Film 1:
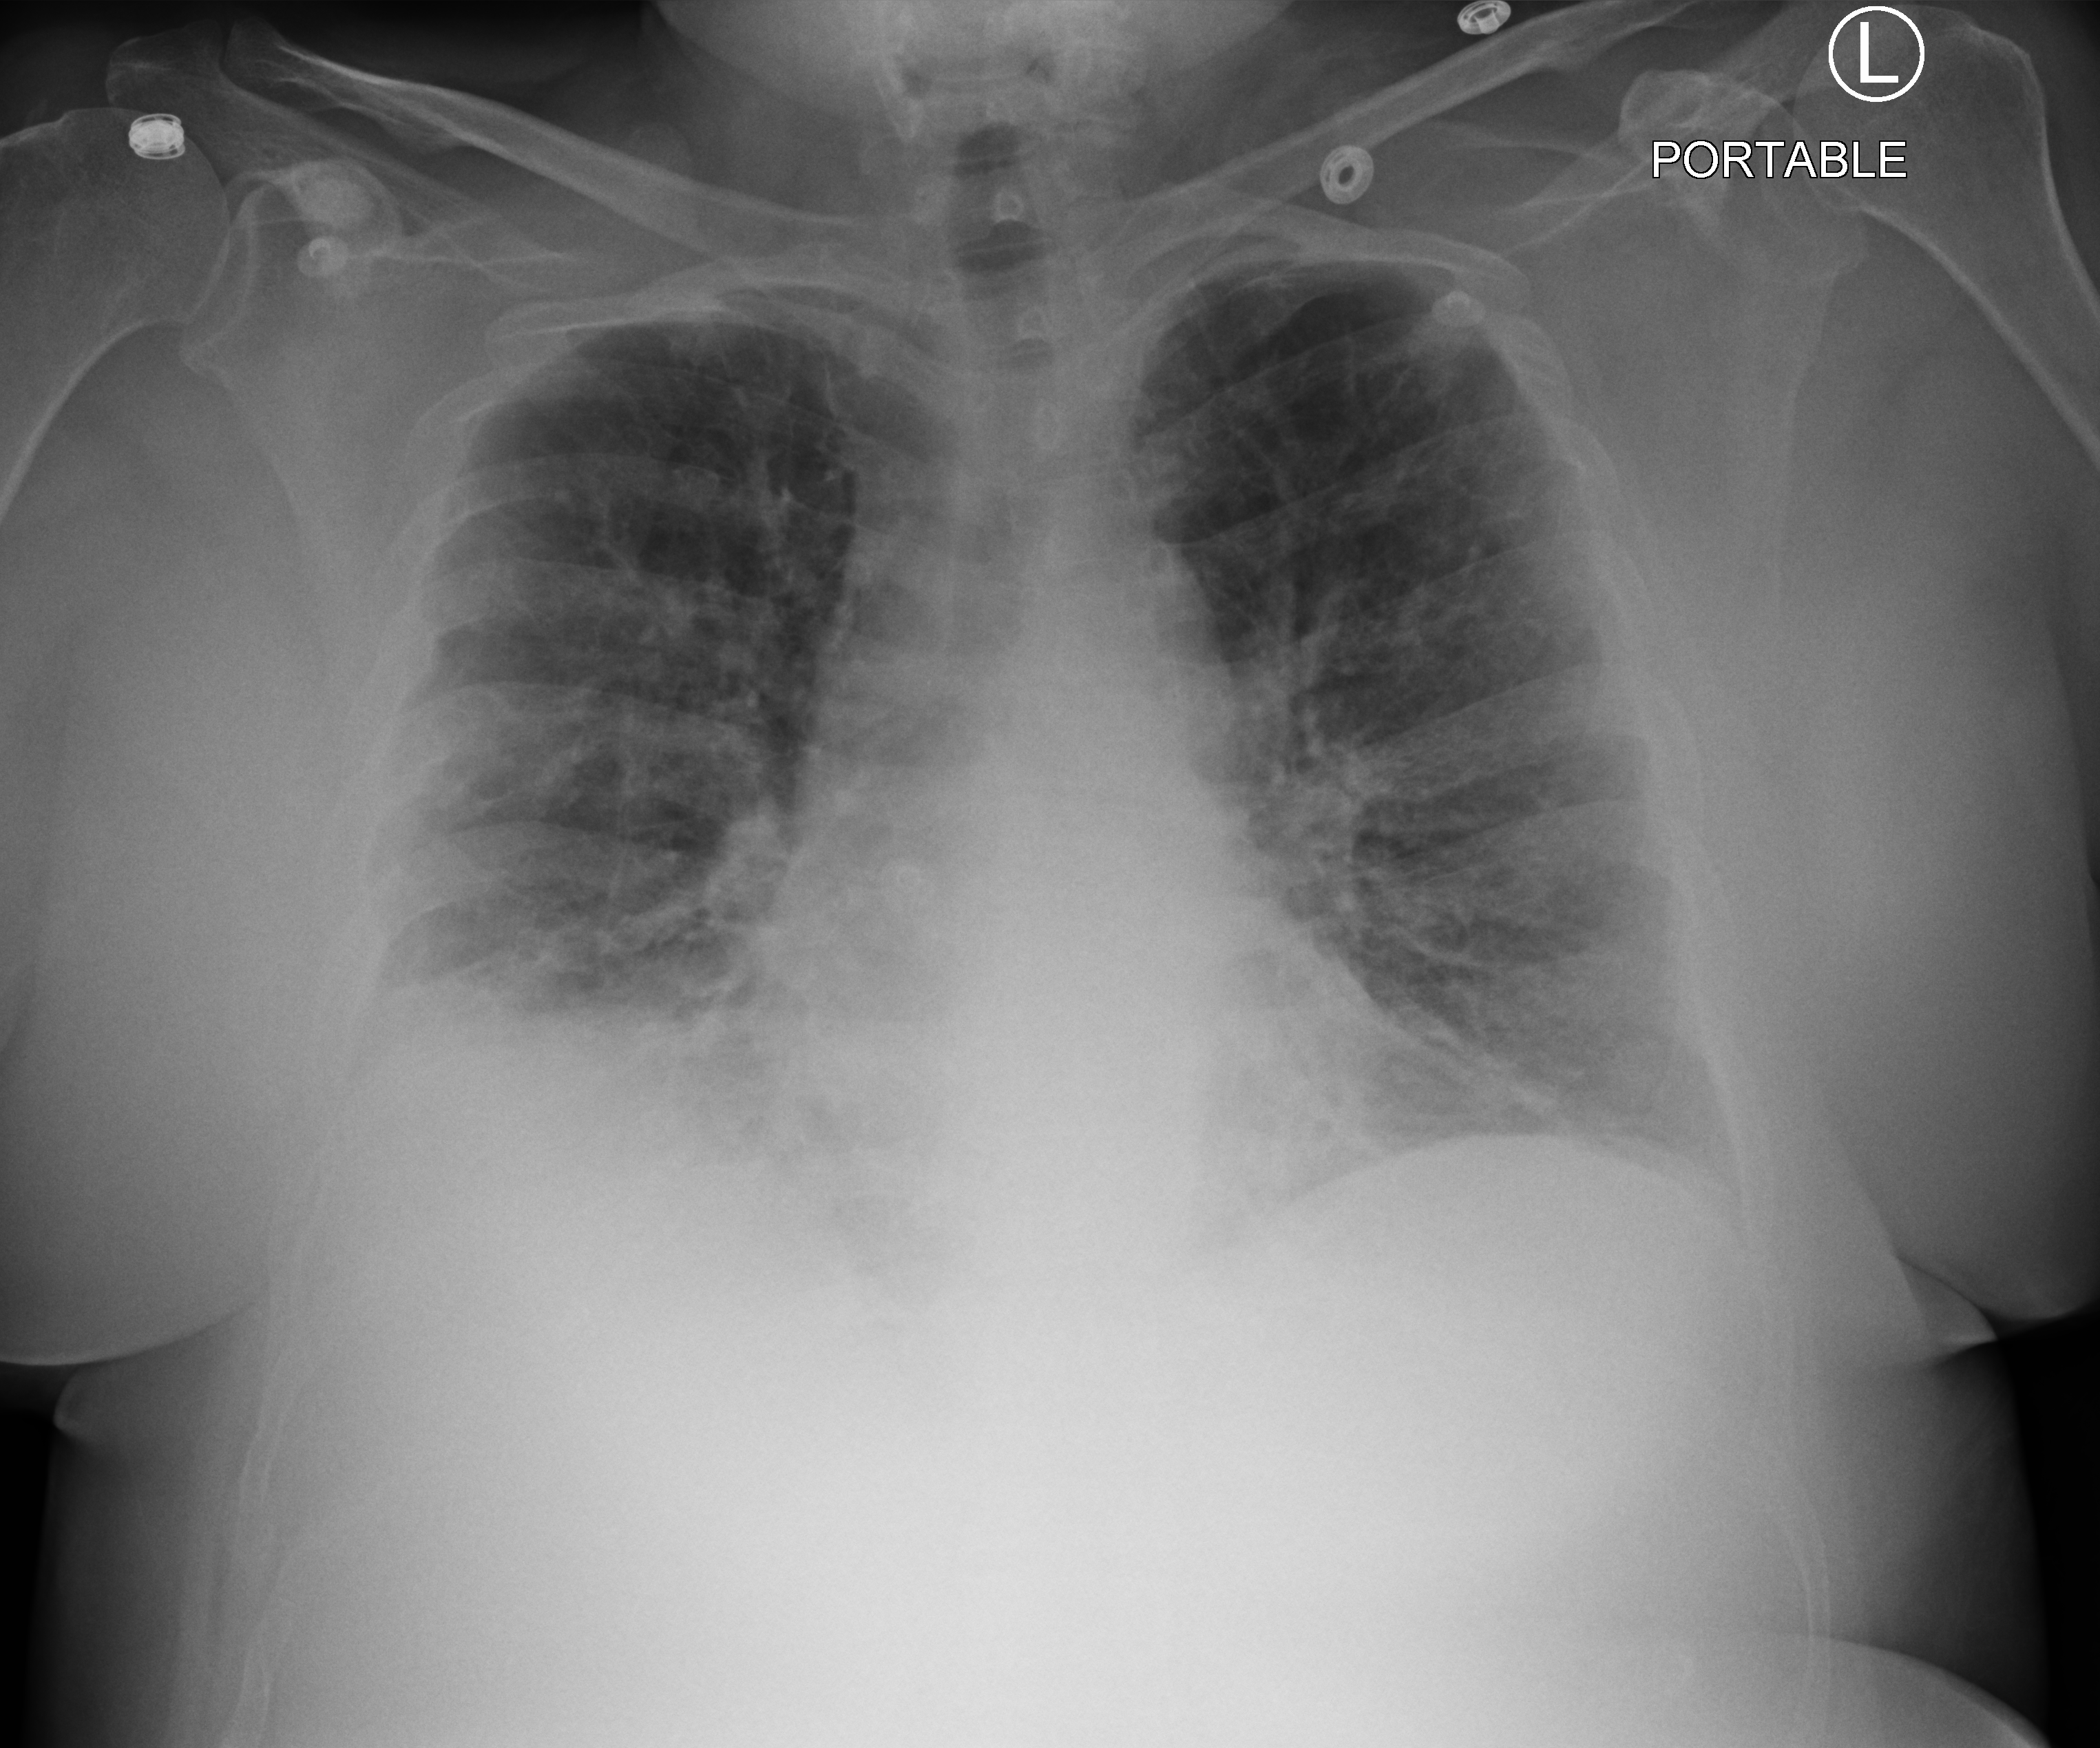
Frontal chest radiograph.
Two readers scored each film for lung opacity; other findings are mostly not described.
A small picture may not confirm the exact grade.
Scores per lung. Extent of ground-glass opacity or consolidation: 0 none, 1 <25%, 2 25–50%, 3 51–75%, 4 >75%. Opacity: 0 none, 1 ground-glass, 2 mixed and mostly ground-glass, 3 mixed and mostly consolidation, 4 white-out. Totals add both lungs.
Reader 1: extent right 1, left 1 (total 2); opacity right 2, left 1 (total 3).
Reader 2: extent right 1, left 1 (total 2); opacity right 1, left 1 (total 2).
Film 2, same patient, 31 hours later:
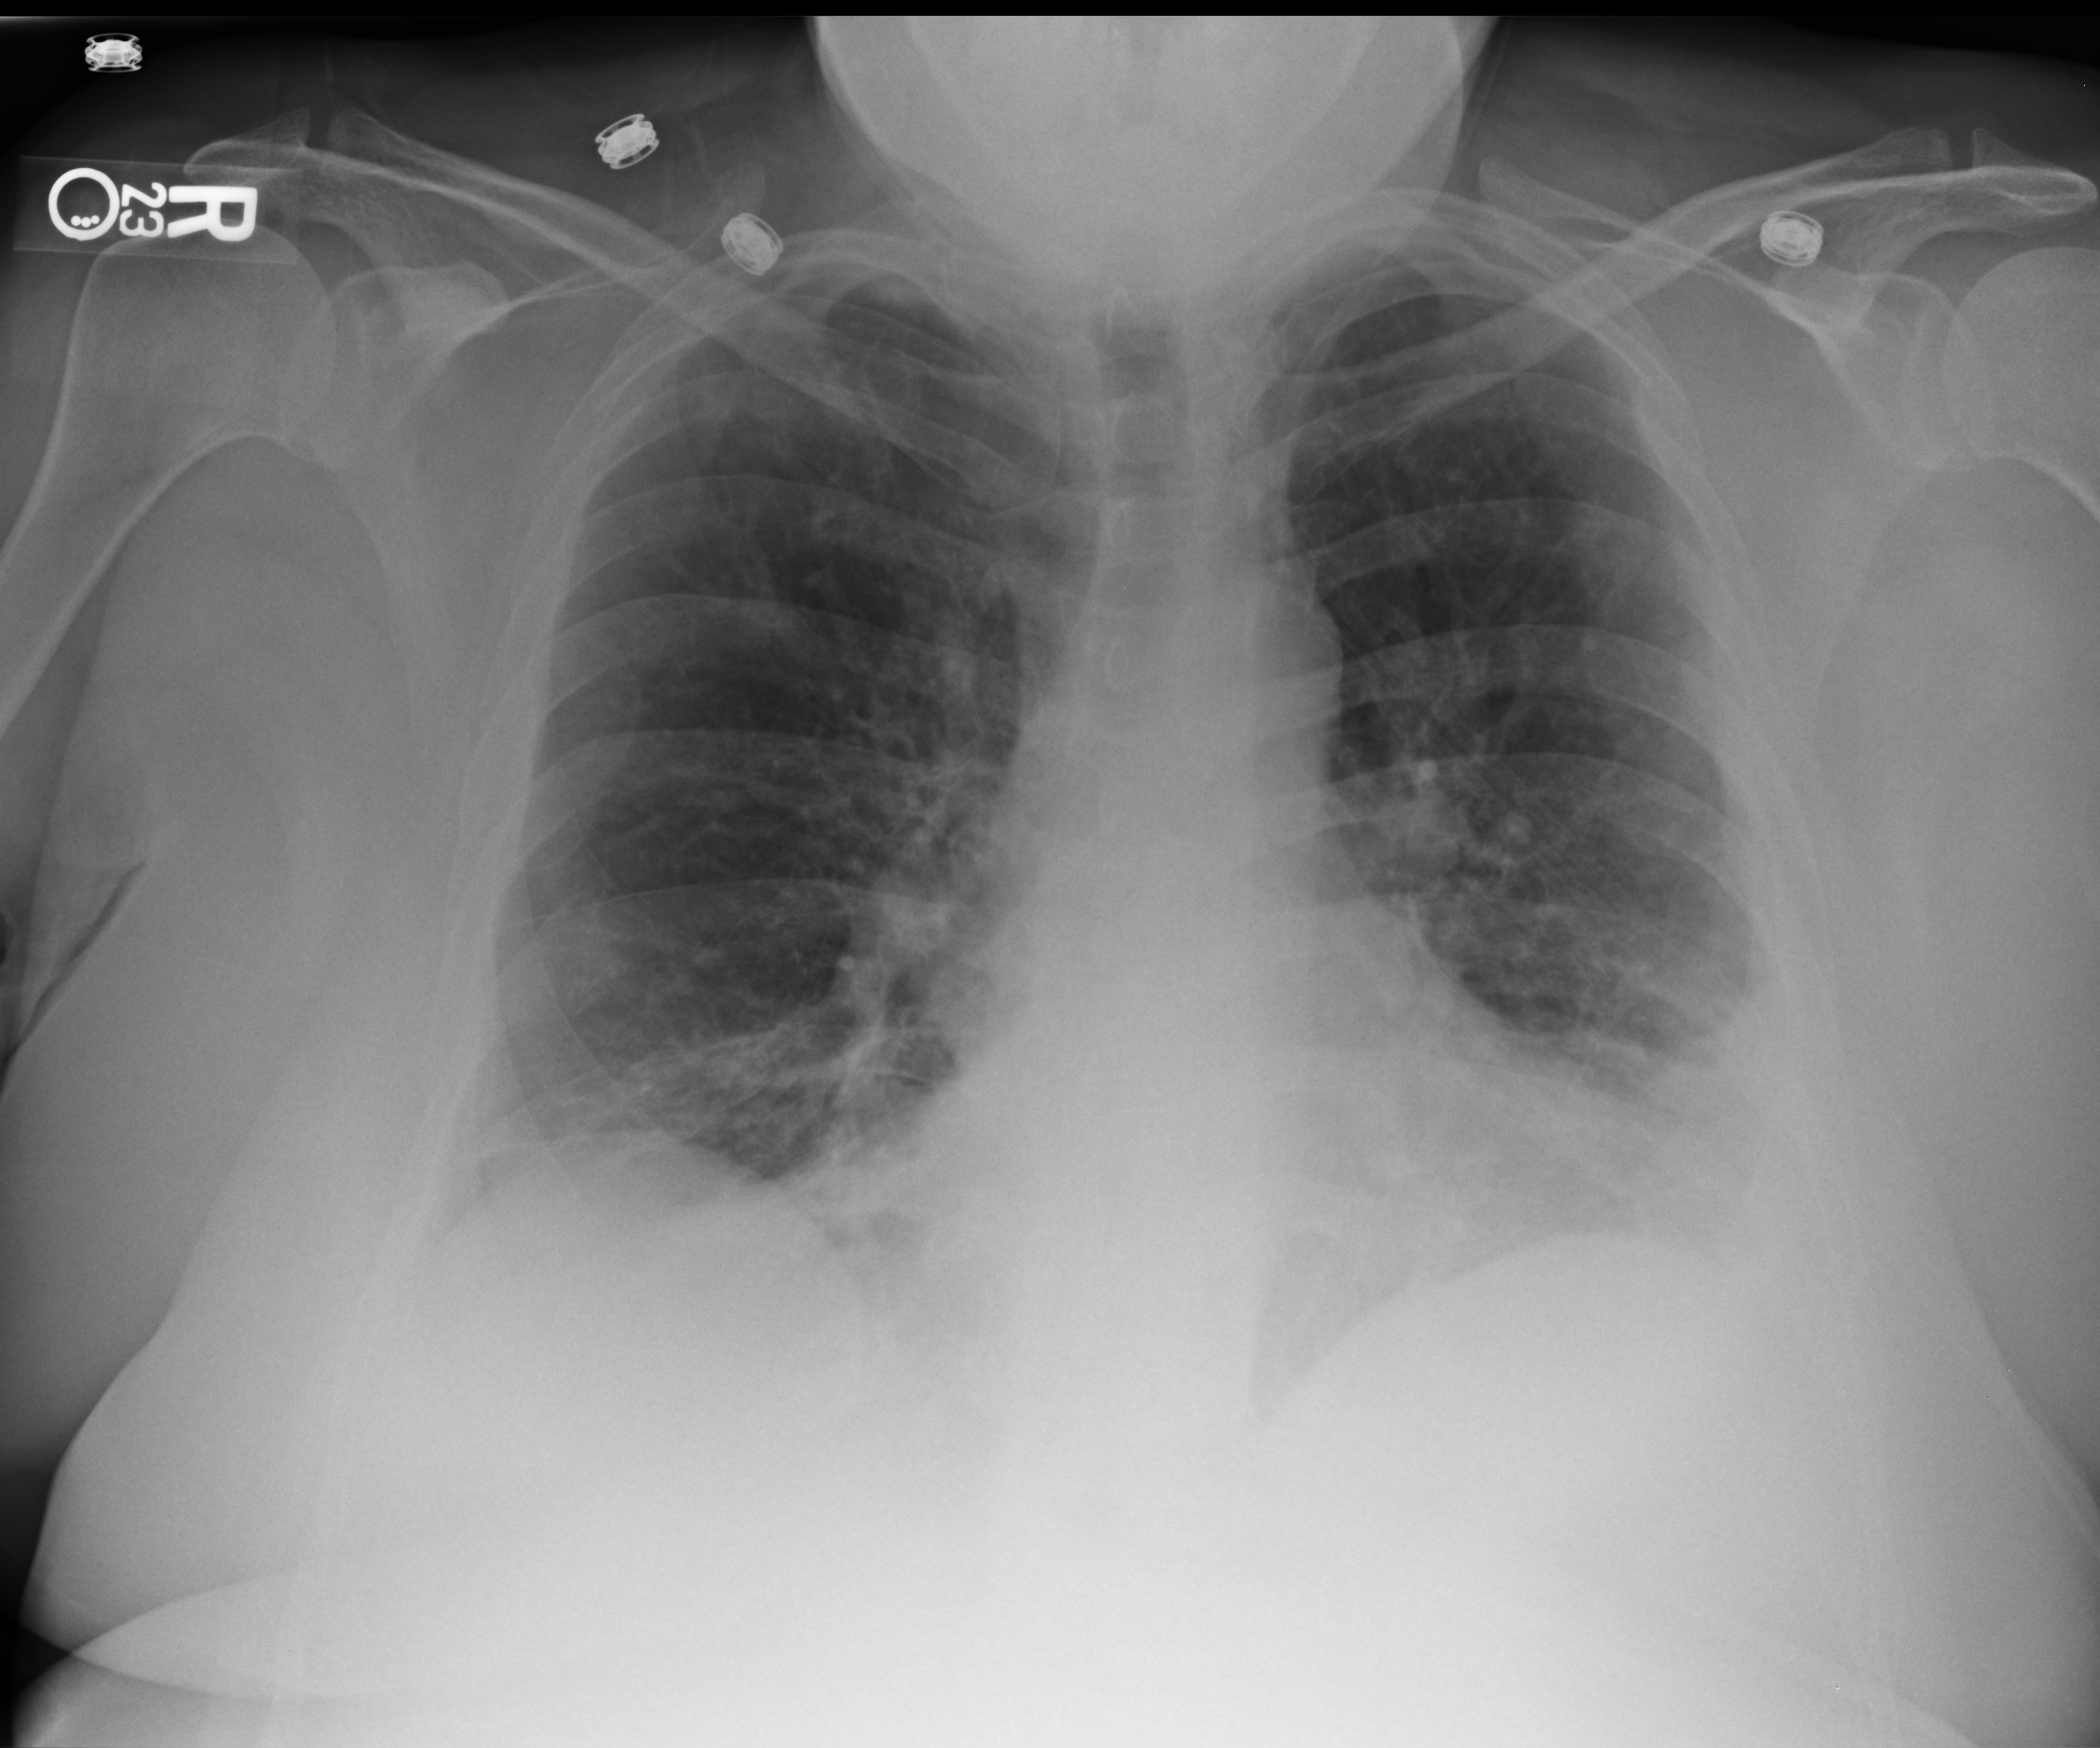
Reader 1: extent right 1, left 1 (total 2); opacity right 1, left 2 (total 3).
Reader 2: extent right 1, left 1 (total 2); opacity right 2, left 2 (total 4).
Mean total extent is 2 of 8 on both the first and the last film.